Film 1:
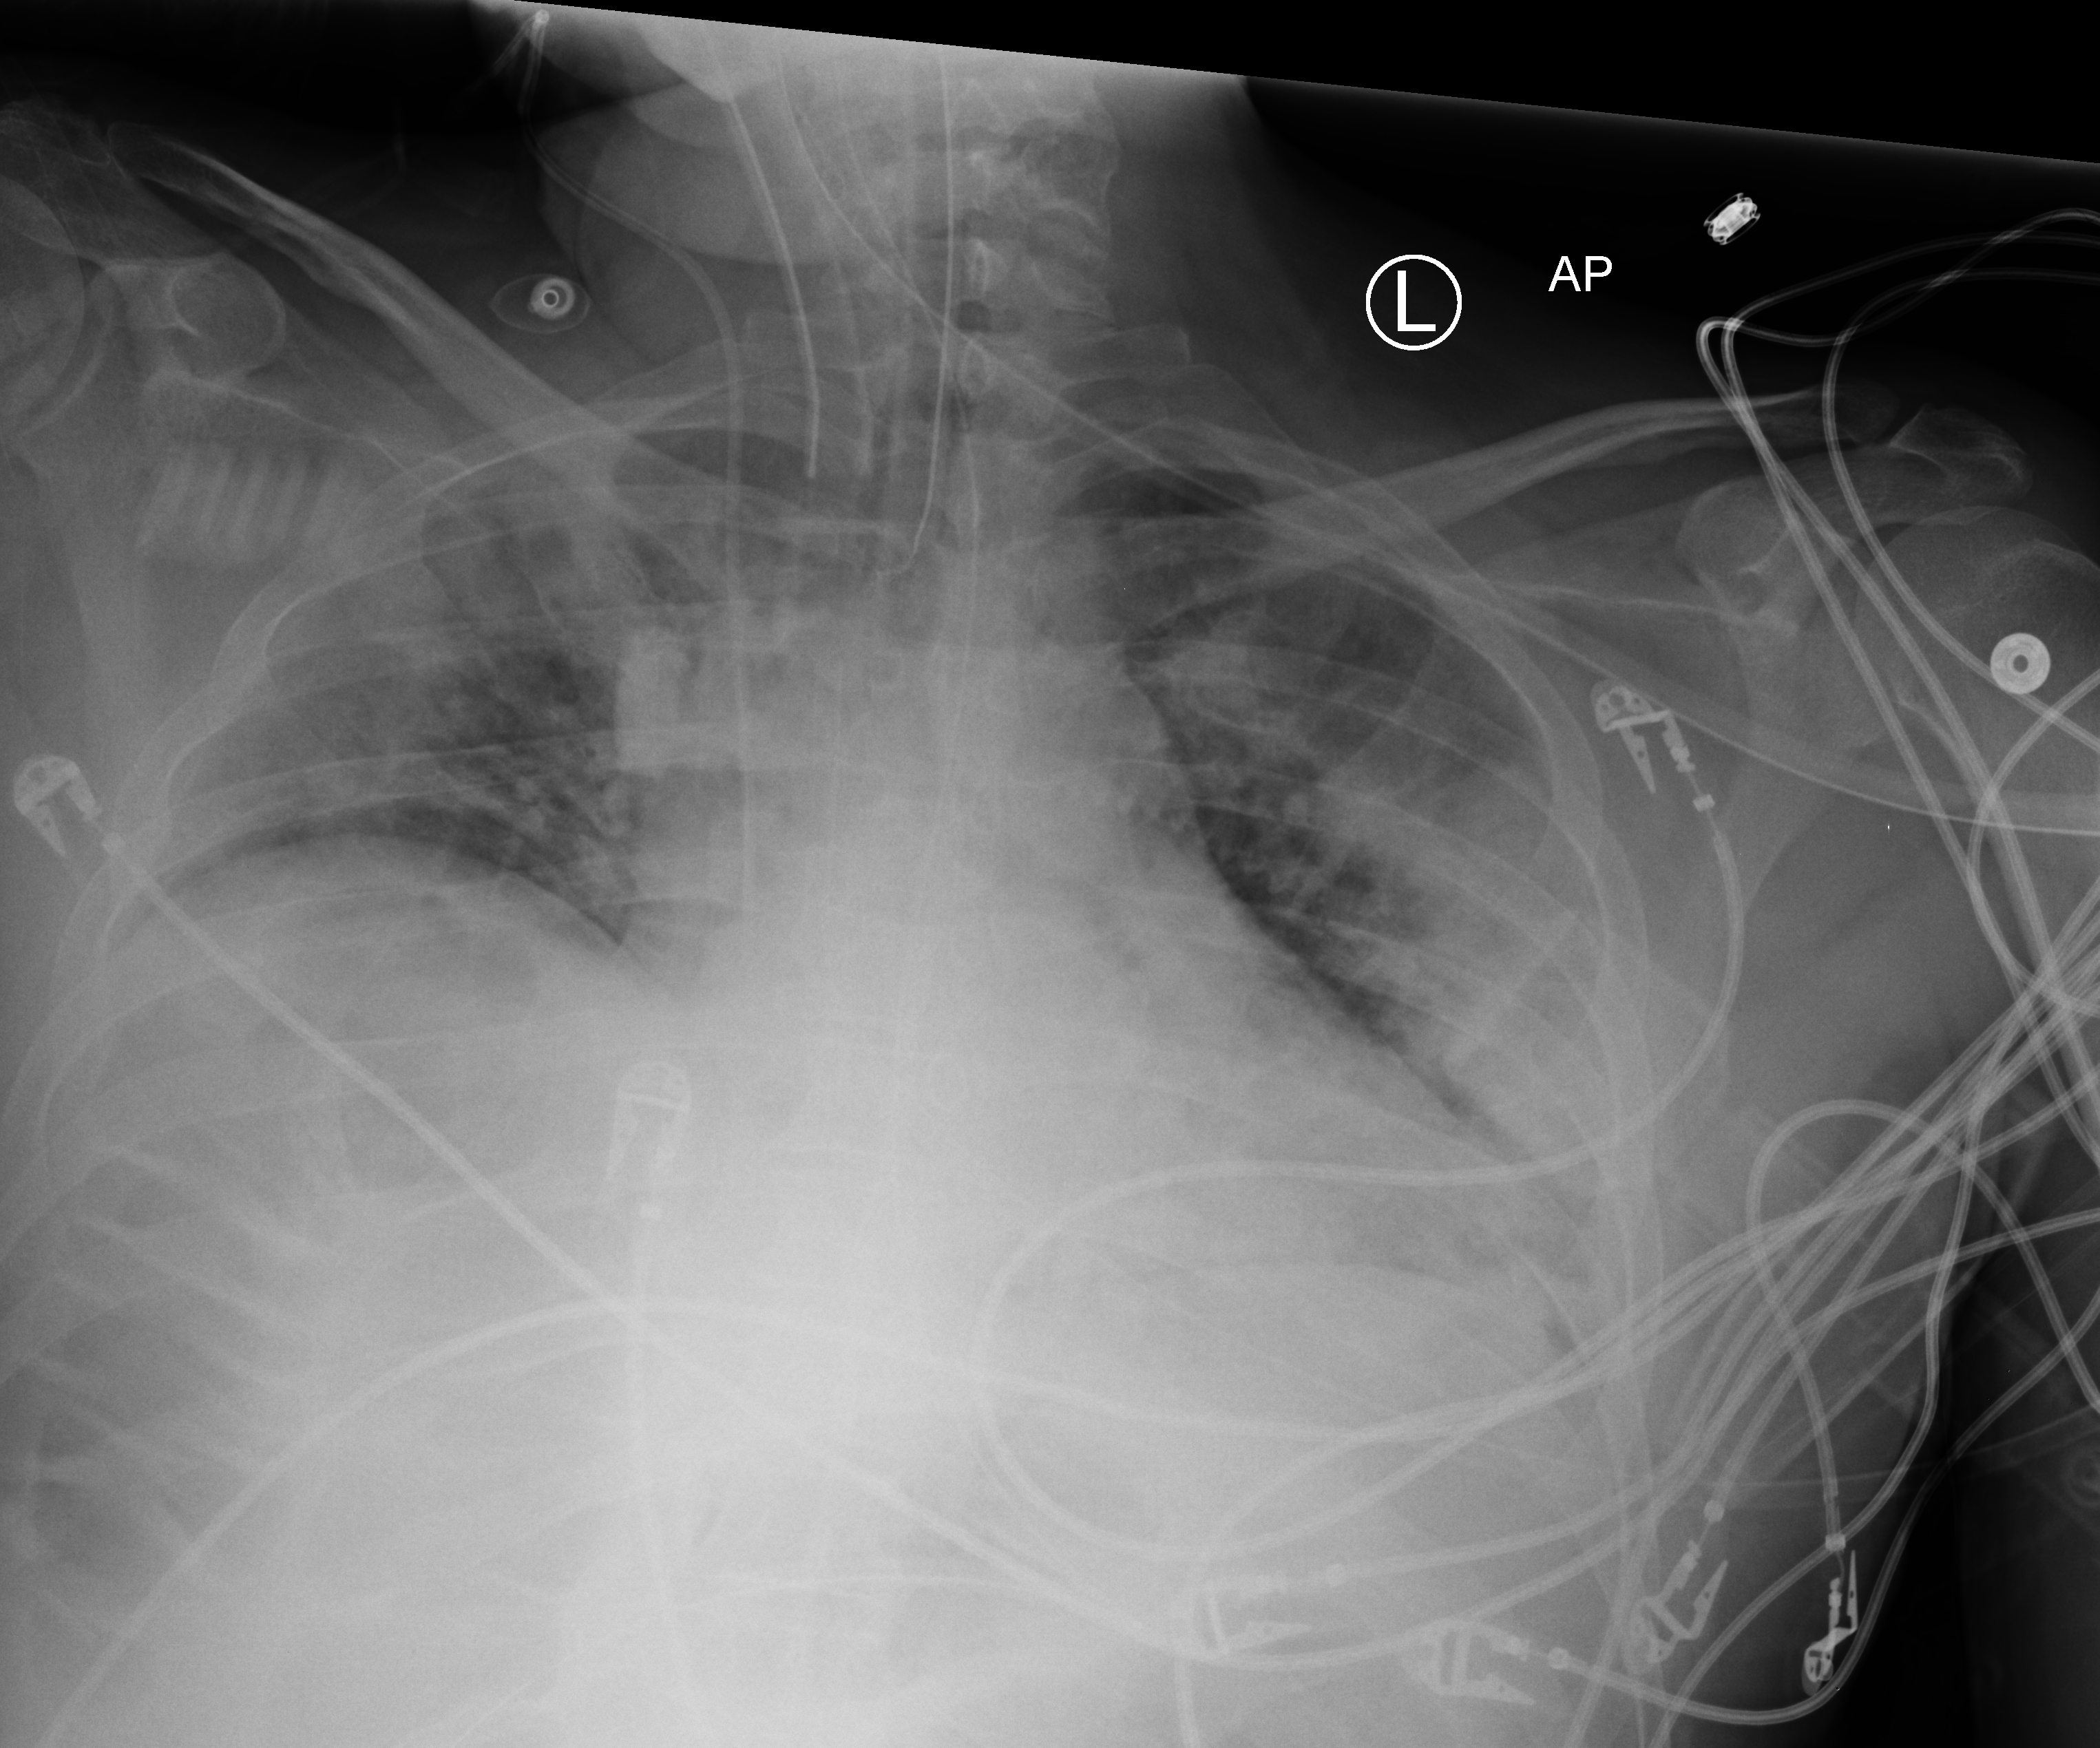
Frontal chest radiograph.
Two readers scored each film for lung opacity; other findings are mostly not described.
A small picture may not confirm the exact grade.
Right lung: mixed opacity, mostly ground-glass, involving over 75%. Left lung: mixed opacity, mostly ground-glass, involving over 75%.
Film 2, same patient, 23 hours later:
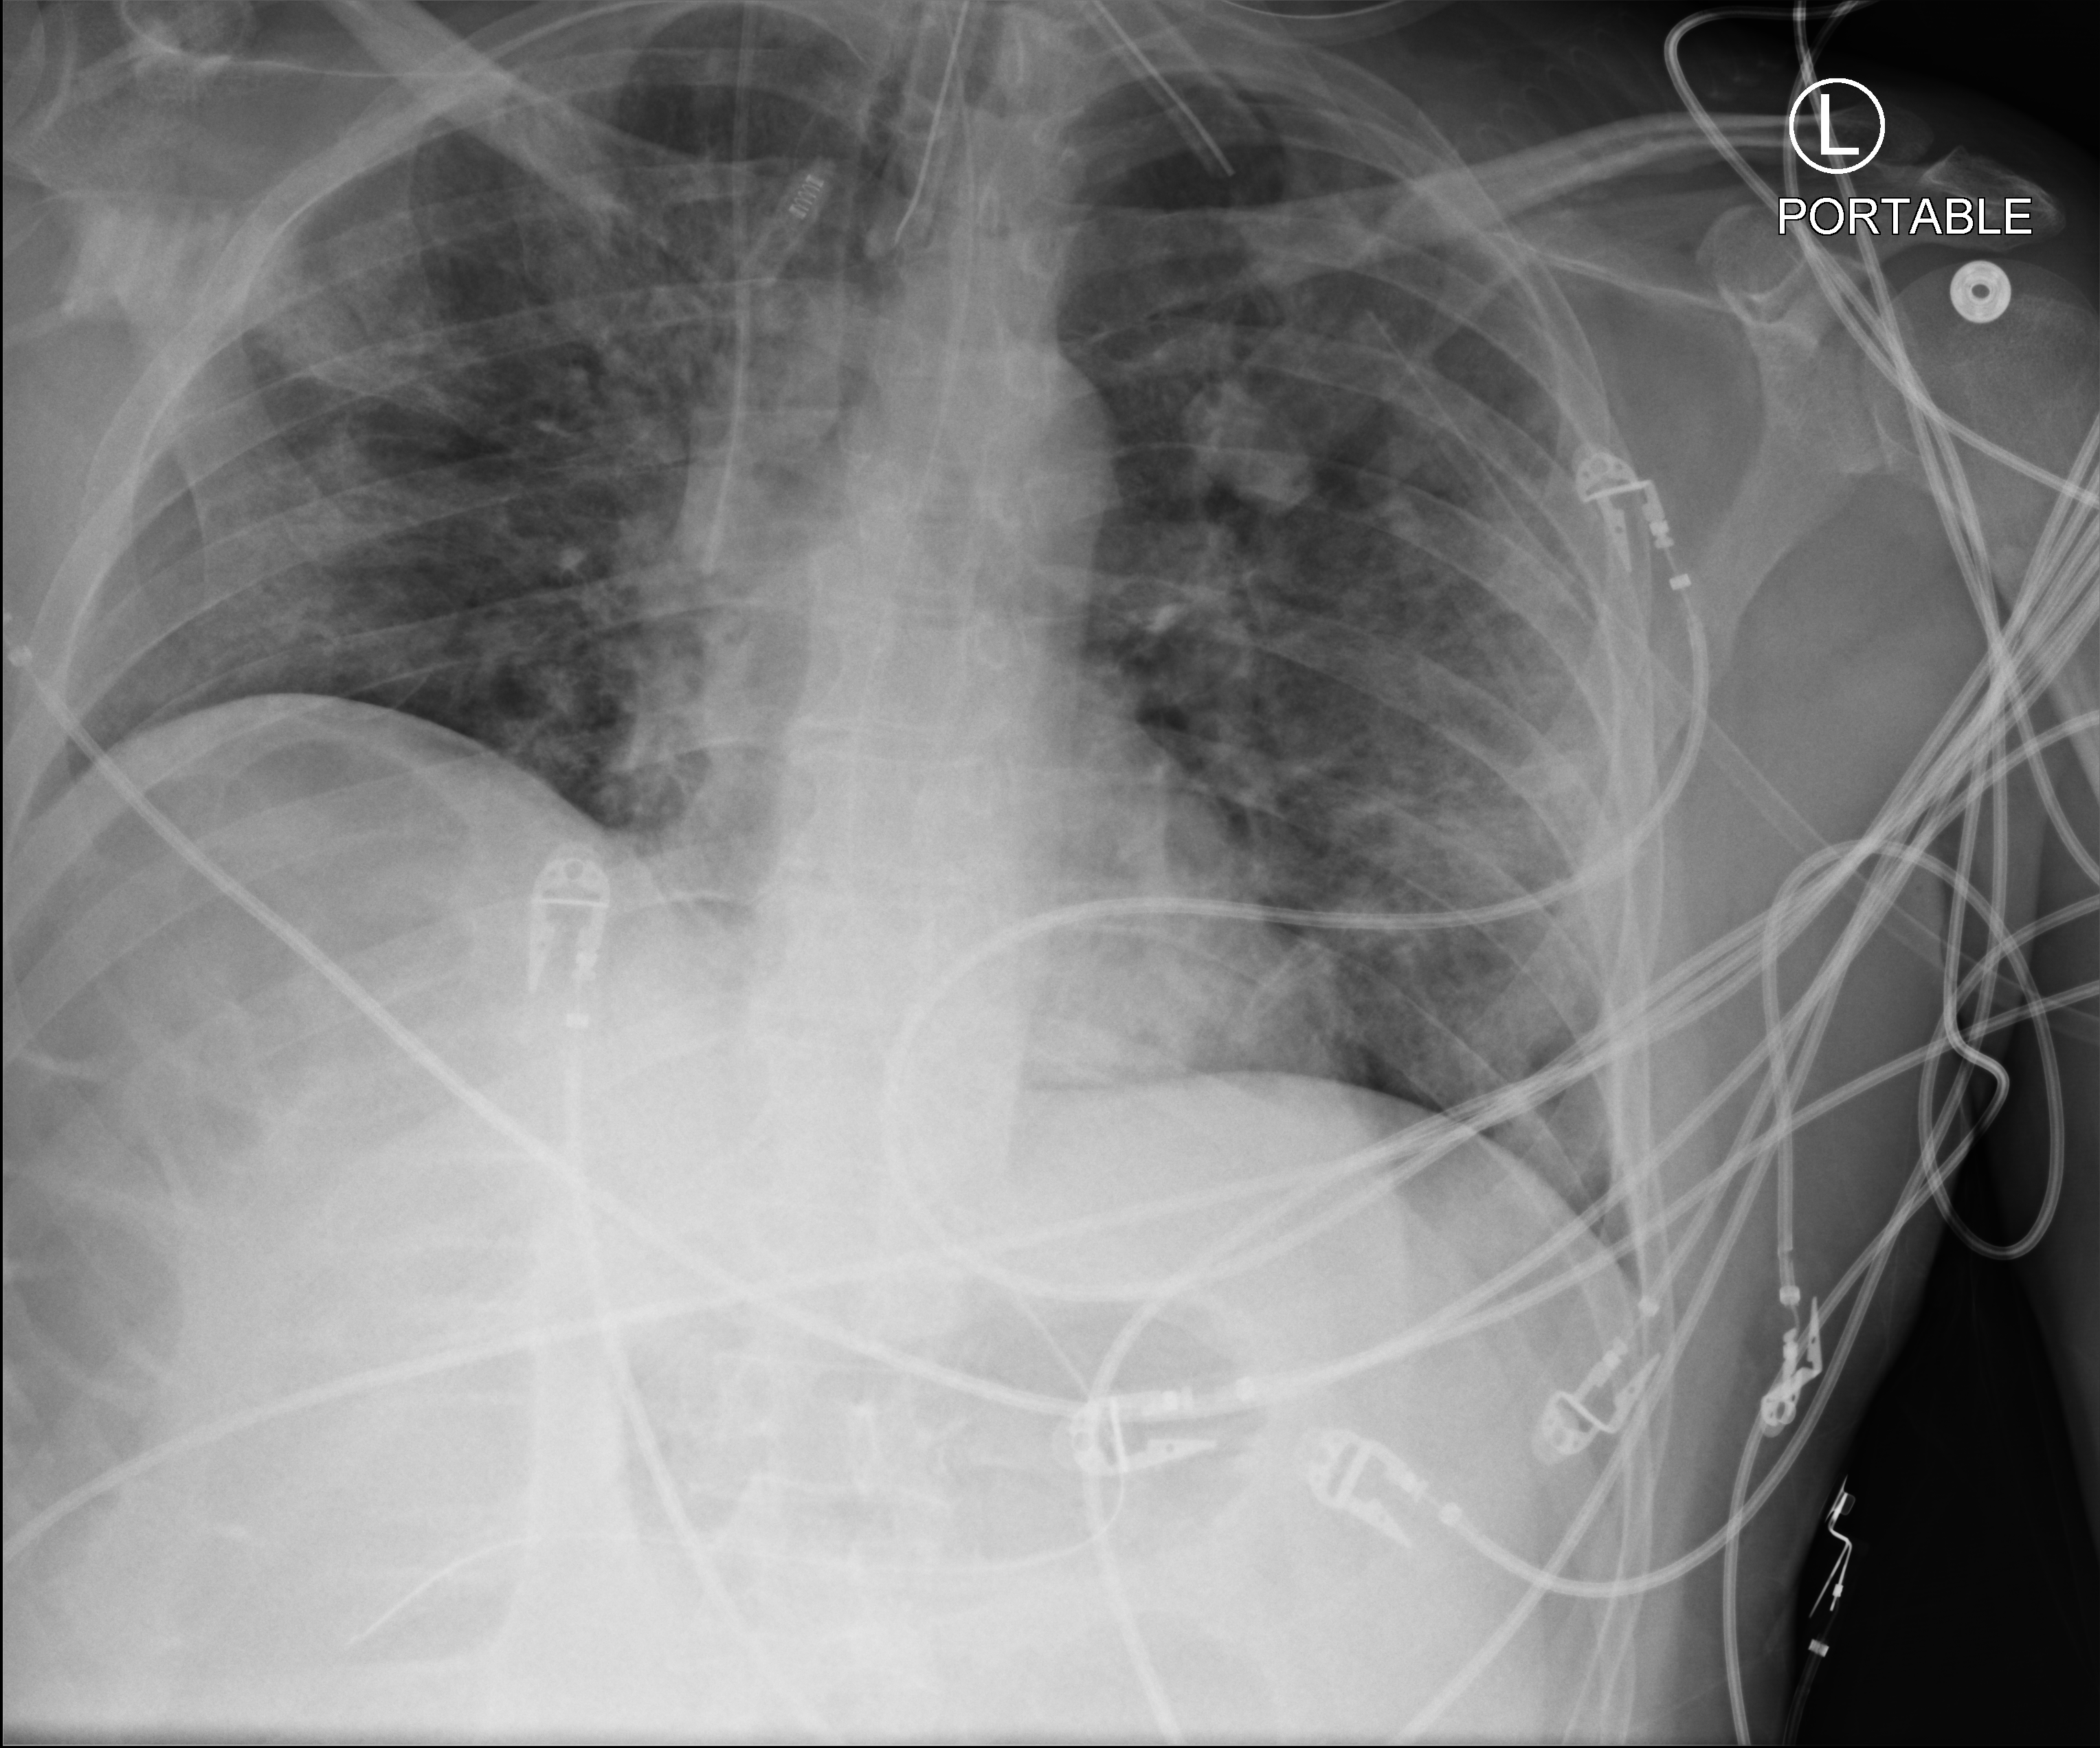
Right lung: mixed opacity, mostly ground-glass, involving over 75%. Left lung: mixed opacity, mostly ground-glass, involving over 75%.
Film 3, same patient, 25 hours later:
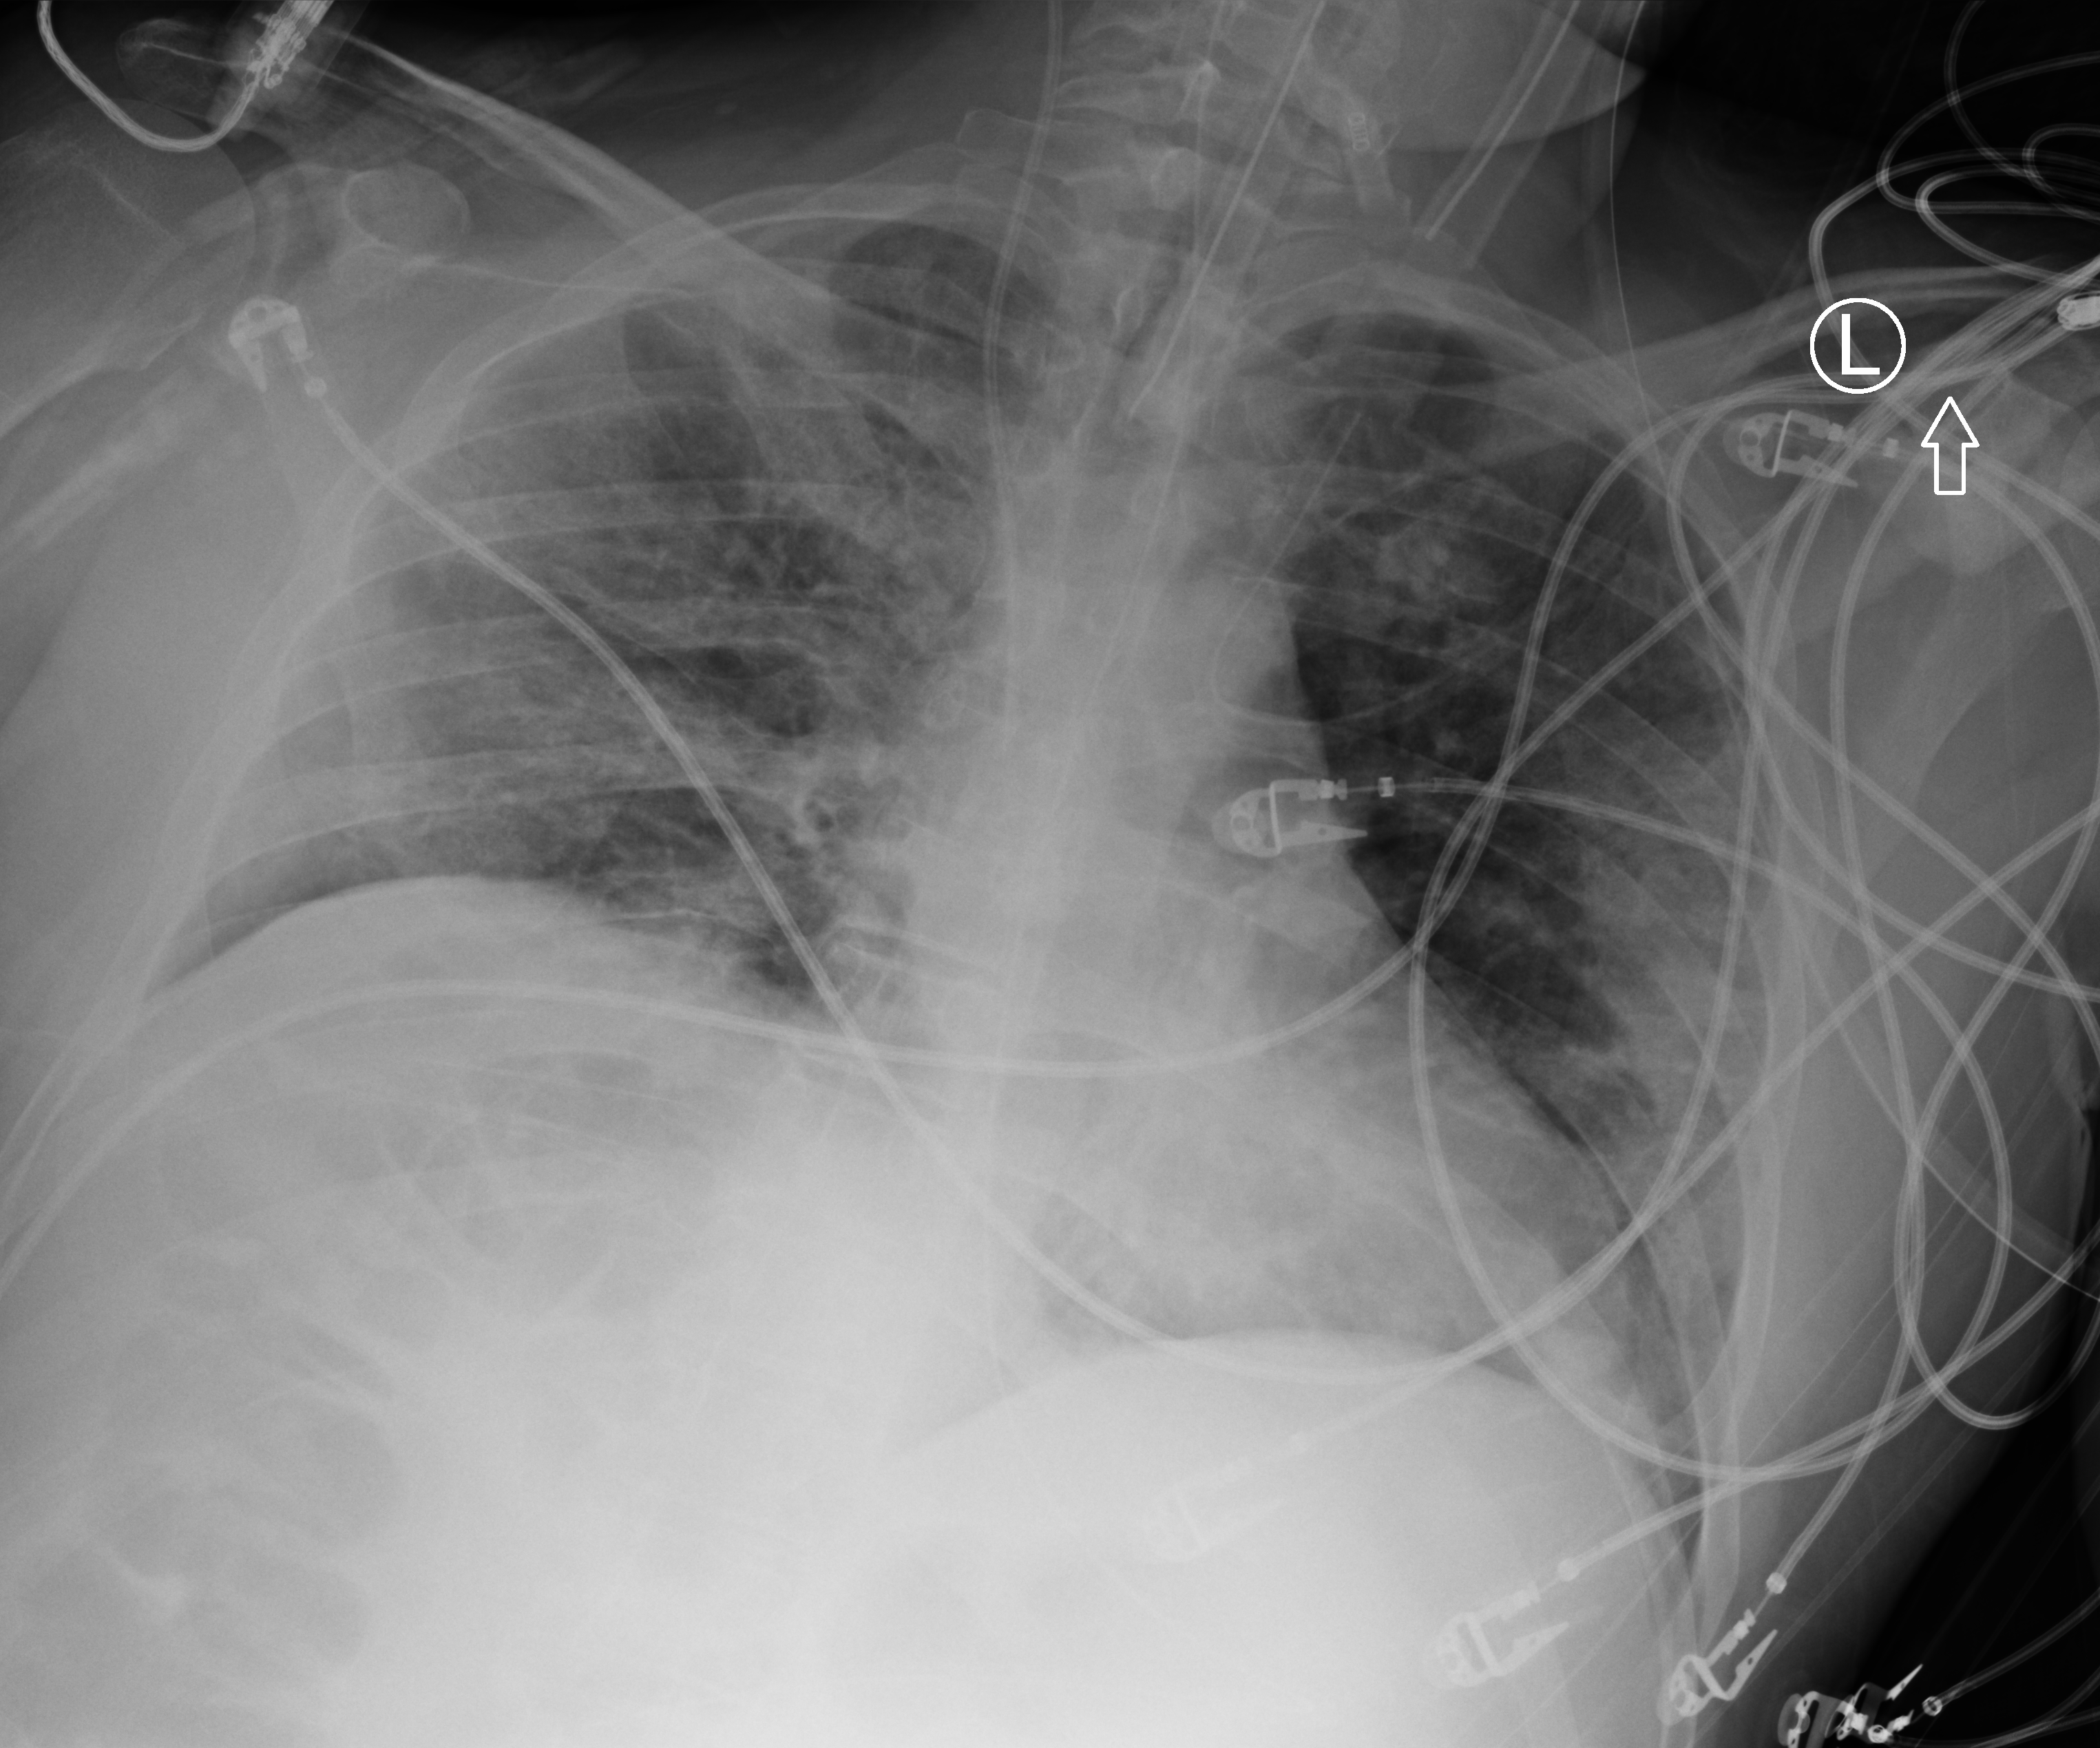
Right lung: mixed opacity, mostly ground-glass, involving over 75%. Left lung: mixed opacity, mostly ground-glass, involving 51–75%.
From the first film to the last, mean total extent fell from 8 to 7 of 8.